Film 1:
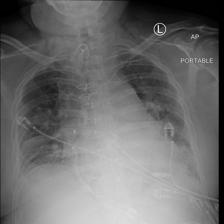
Chest X-ray, frontal view.
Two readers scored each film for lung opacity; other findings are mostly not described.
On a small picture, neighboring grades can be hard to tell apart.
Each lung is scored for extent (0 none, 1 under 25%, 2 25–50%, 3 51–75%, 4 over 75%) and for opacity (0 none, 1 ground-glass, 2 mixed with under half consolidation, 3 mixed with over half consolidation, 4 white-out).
Reader 1: extent right 3, left 3 (total 6); opacity right 1, left 2 (total 3).
Reader 2: extent right 3, left 3 (total 6); opacity right 2, left 2 (total 4).
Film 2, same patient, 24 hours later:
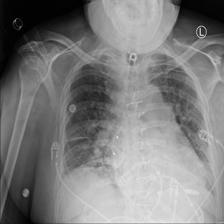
Reader 1: extent right 2, left 2 (total 4); opacity right 1, left 1 (total 2).
Reader 2: extent right 2, left 4 (total 6); opacity right 2, left 2 (total 4).
Mean total extent fell from 6 of 8 on the first film to 5 on the last.